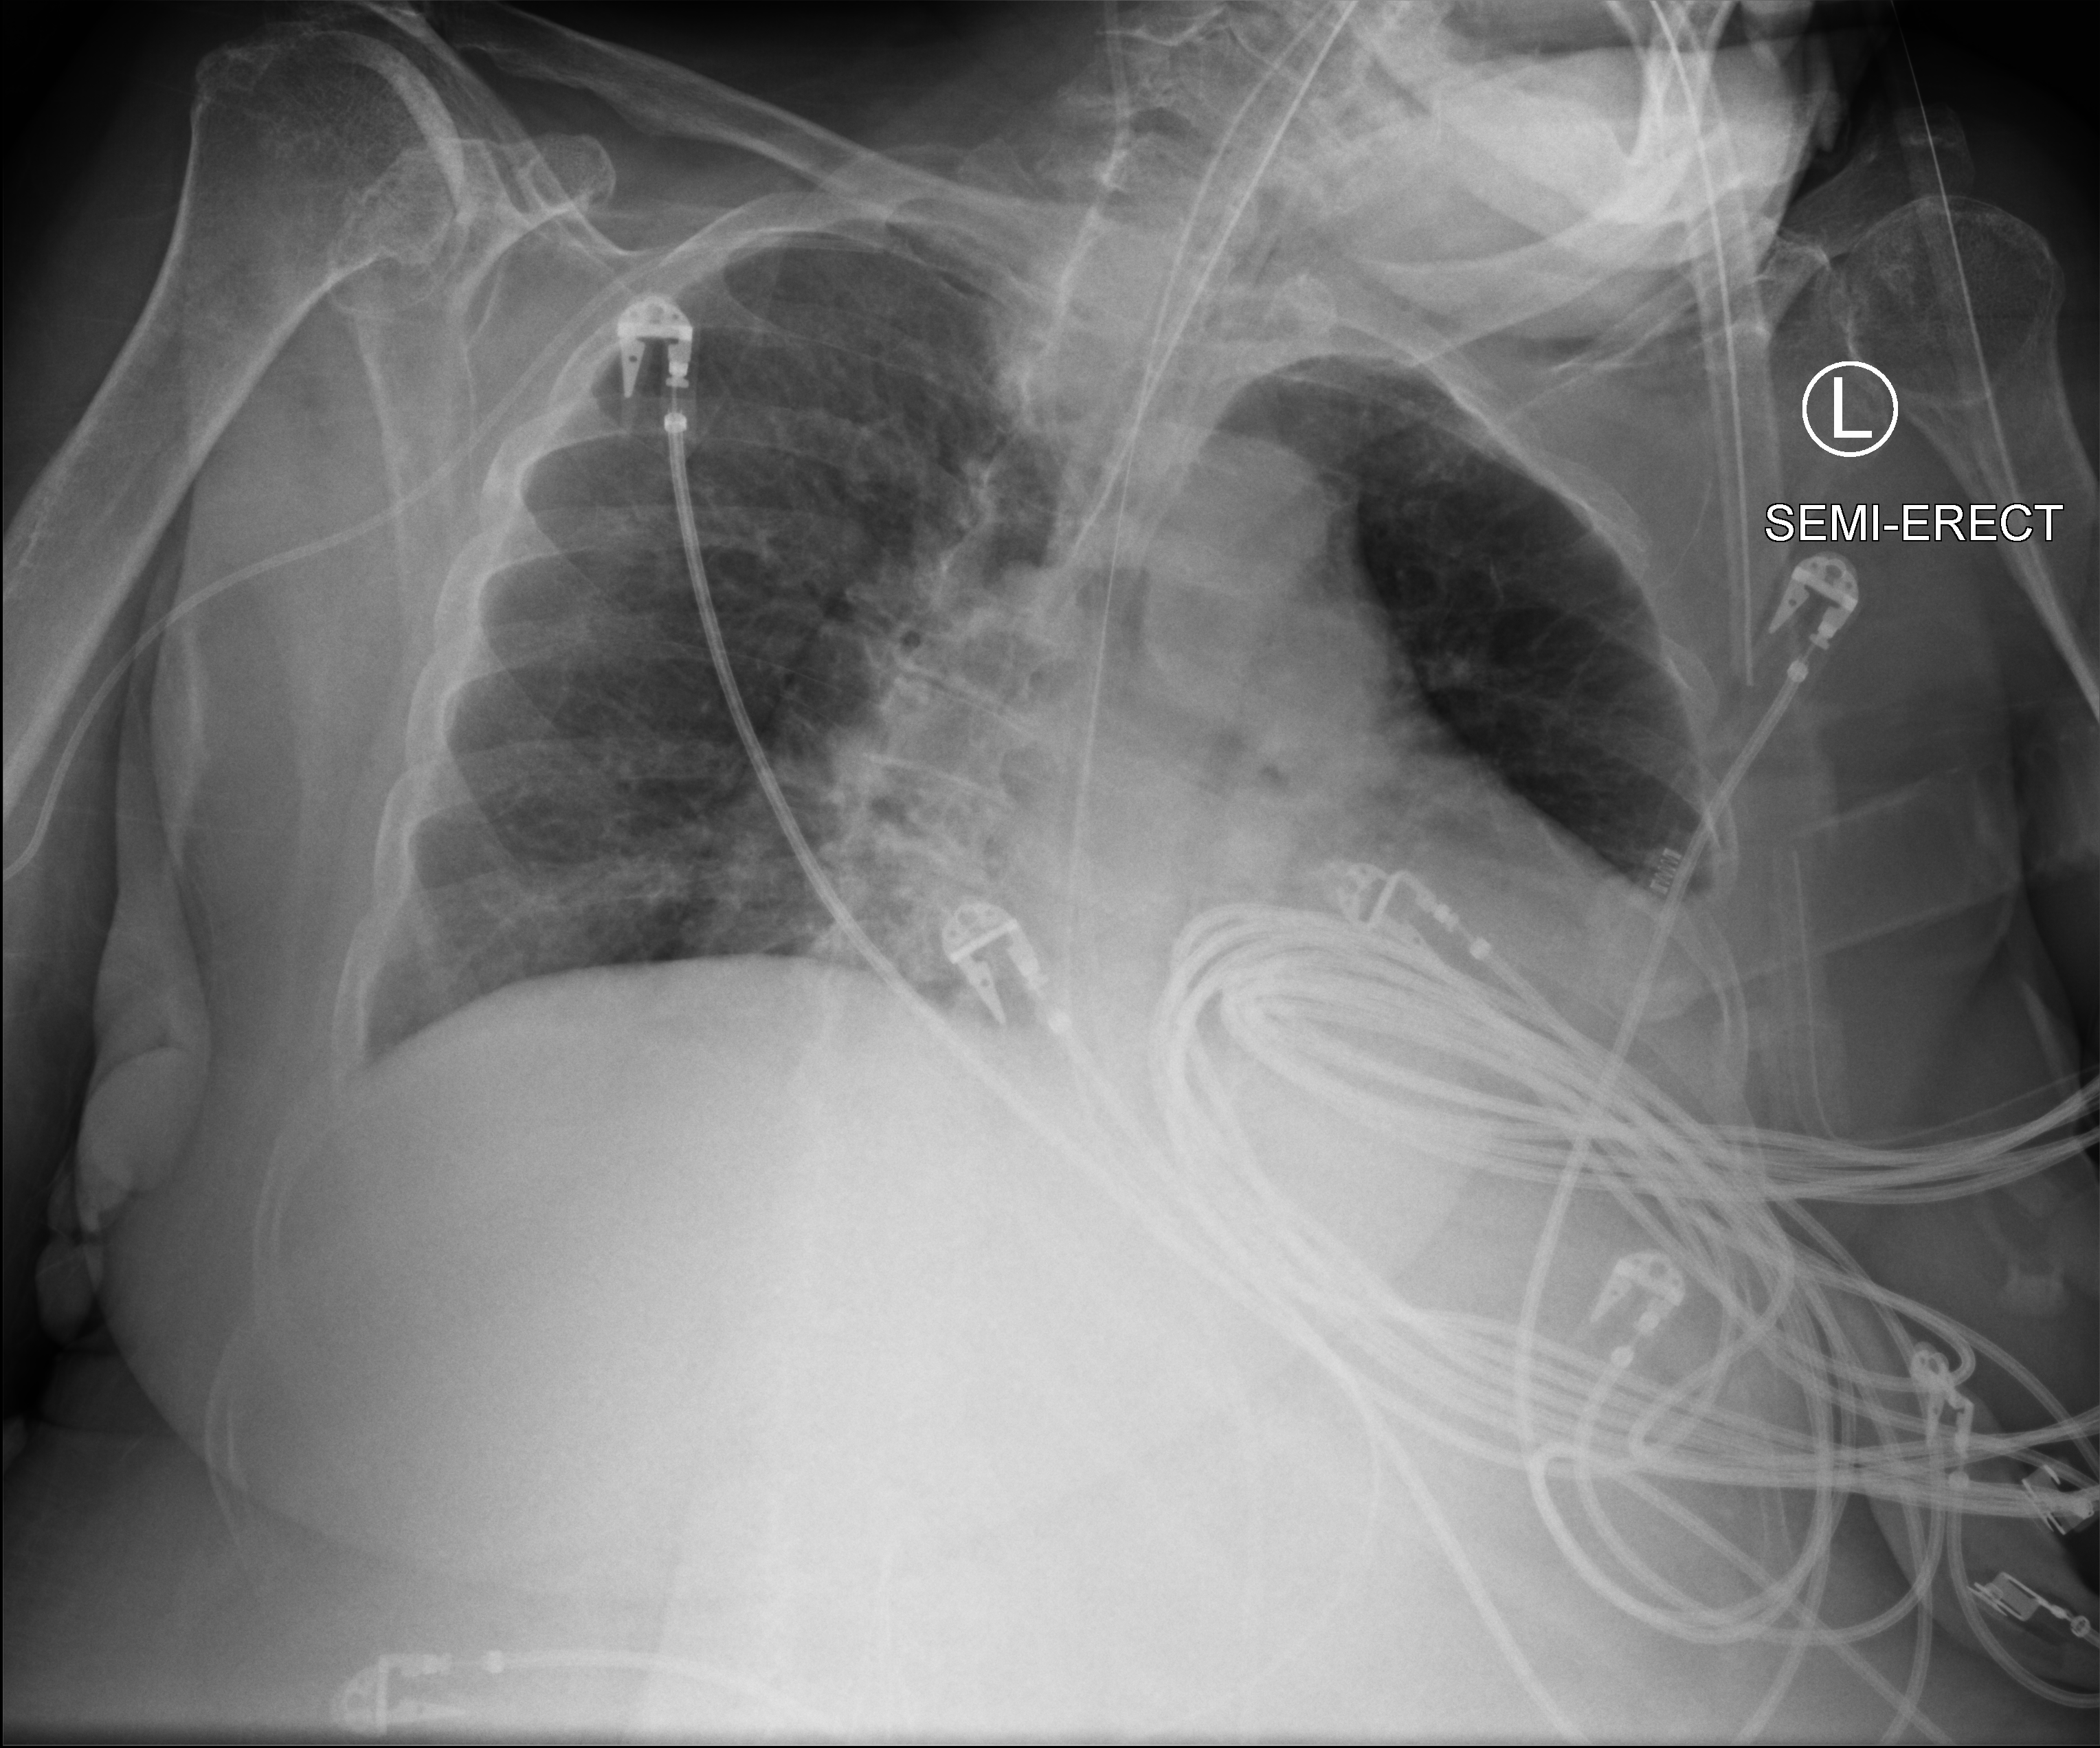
Frontal chest film.
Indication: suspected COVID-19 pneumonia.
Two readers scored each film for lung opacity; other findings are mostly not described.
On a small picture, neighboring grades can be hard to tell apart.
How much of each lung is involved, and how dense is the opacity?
Both lungs are clear of ground-glass opacity and consolidation.